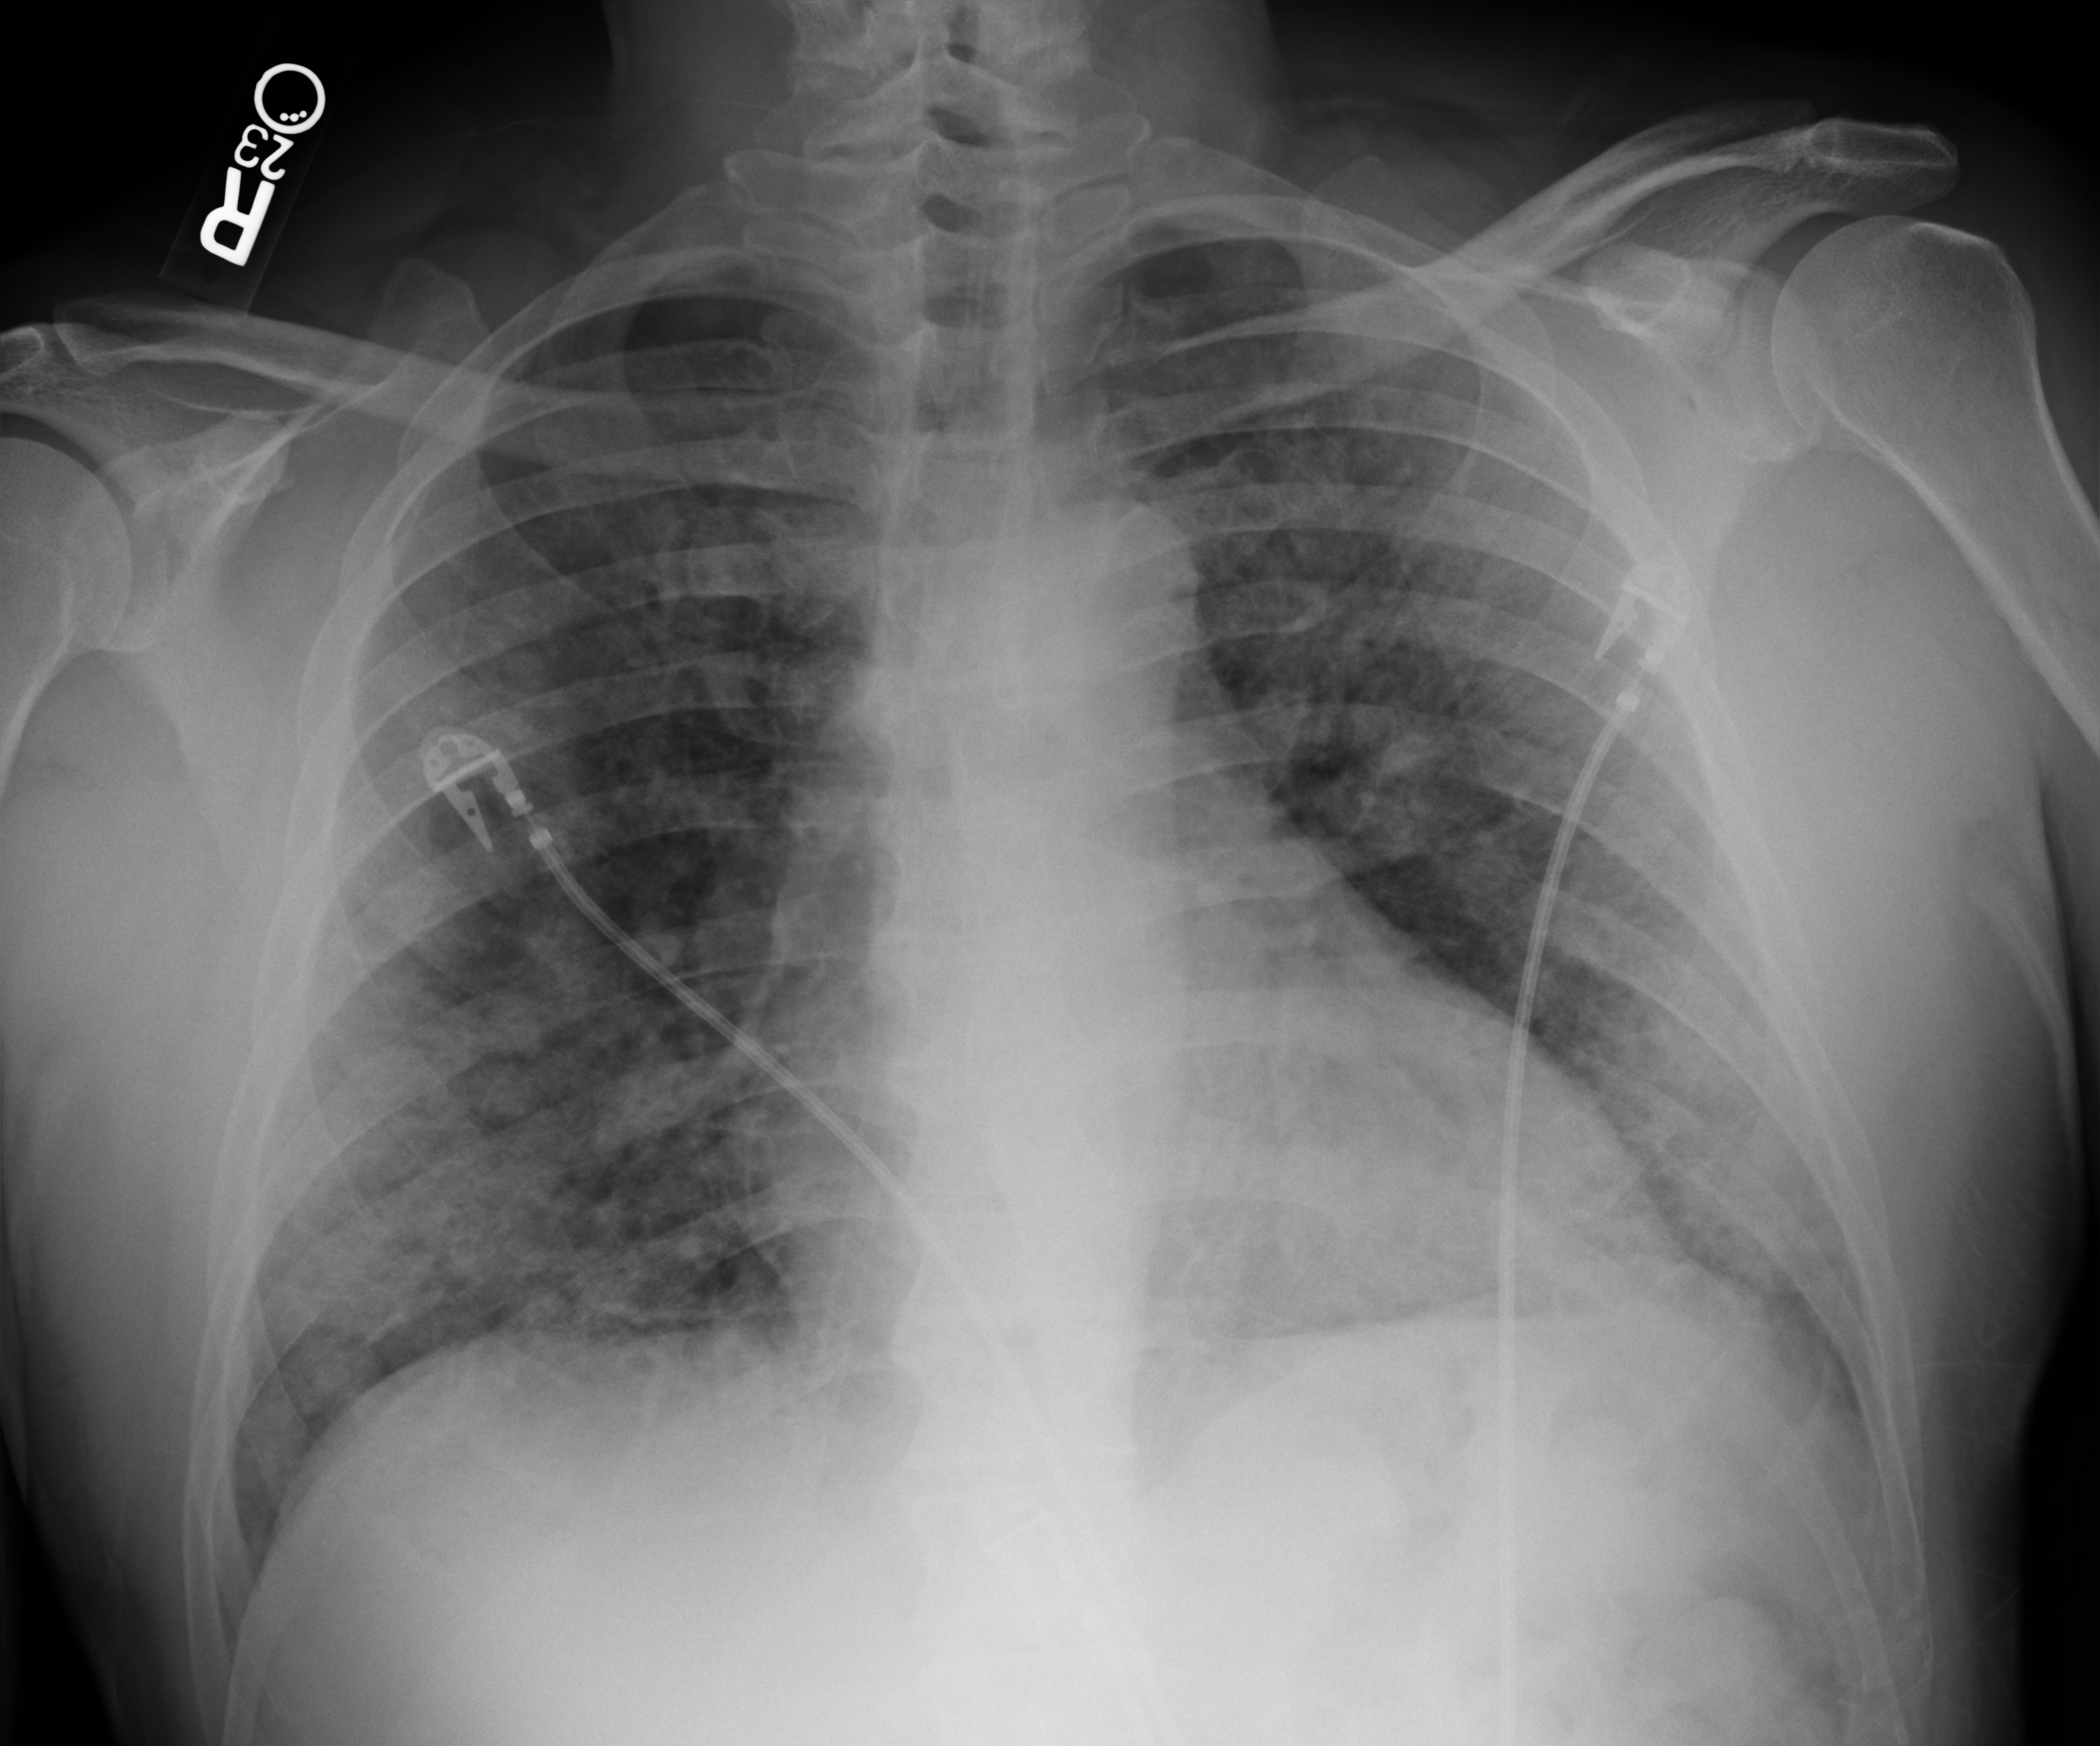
Frontal chest film.
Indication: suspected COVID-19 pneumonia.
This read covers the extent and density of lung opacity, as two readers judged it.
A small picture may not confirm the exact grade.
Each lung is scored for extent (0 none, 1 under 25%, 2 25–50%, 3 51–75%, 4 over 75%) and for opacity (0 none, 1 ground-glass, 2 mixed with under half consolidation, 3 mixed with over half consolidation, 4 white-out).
Reader 1: extent right 3, left 3 (total 6); opacity right 1, left 1 (total 2).
Reader 2: extent right 3, left 3 (total 6); opacity right 1, left 1 (total 2).